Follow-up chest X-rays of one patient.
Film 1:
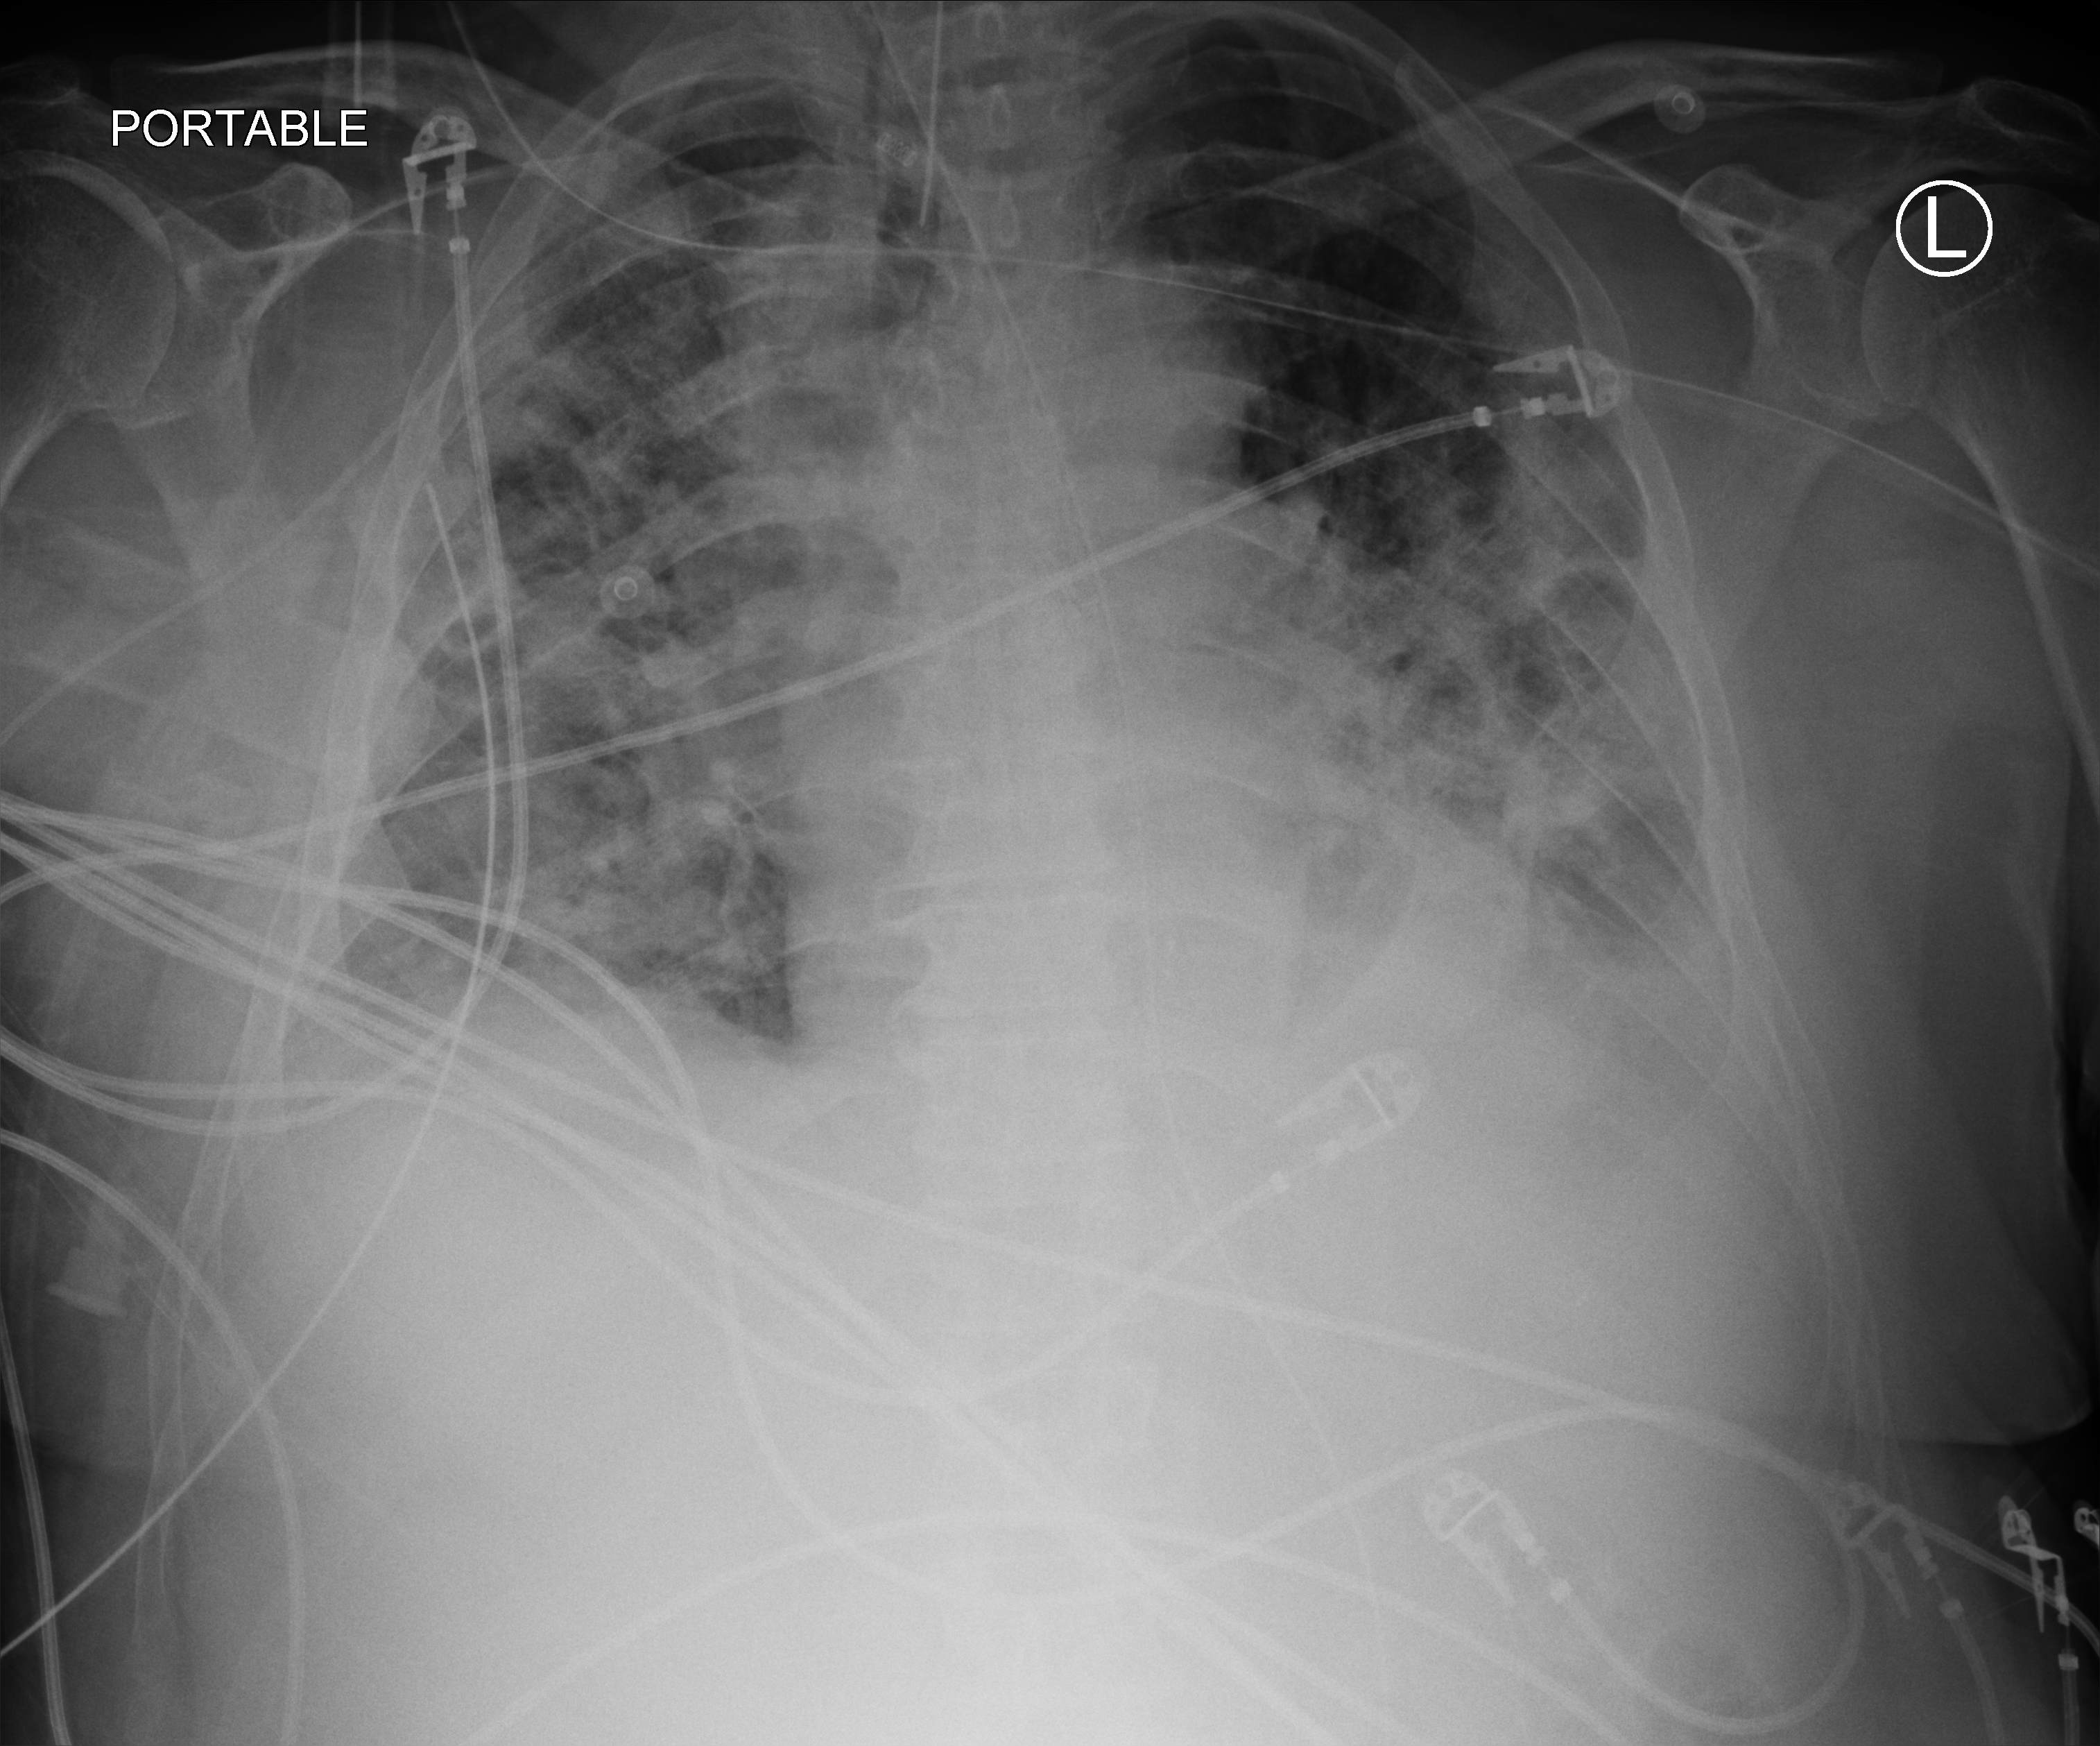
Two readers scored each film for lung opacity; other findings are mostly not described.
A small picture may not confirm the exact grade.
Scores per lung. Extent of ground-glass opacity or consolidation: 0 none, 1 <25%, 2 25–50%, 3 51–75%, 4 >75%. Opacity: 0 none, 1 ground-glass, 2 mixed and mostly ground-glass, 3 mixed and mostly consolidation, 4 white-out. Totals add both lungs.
Reader 1: extent right 4, left 3 (total 7); opacity right 3, left 3 (total 6).
Reader 2: extent right 4, left 3 (total 7); opacity right 3, left 3 (total 6).
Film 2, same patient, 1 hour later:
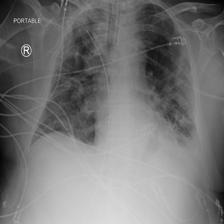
Reader 1: extent right 3, left 3 (total 6); opacity right 2, left 2 (total 4).
Reader 2: extent right 3, left 3 (total 6); opacity right 3, left 2 (total 5).
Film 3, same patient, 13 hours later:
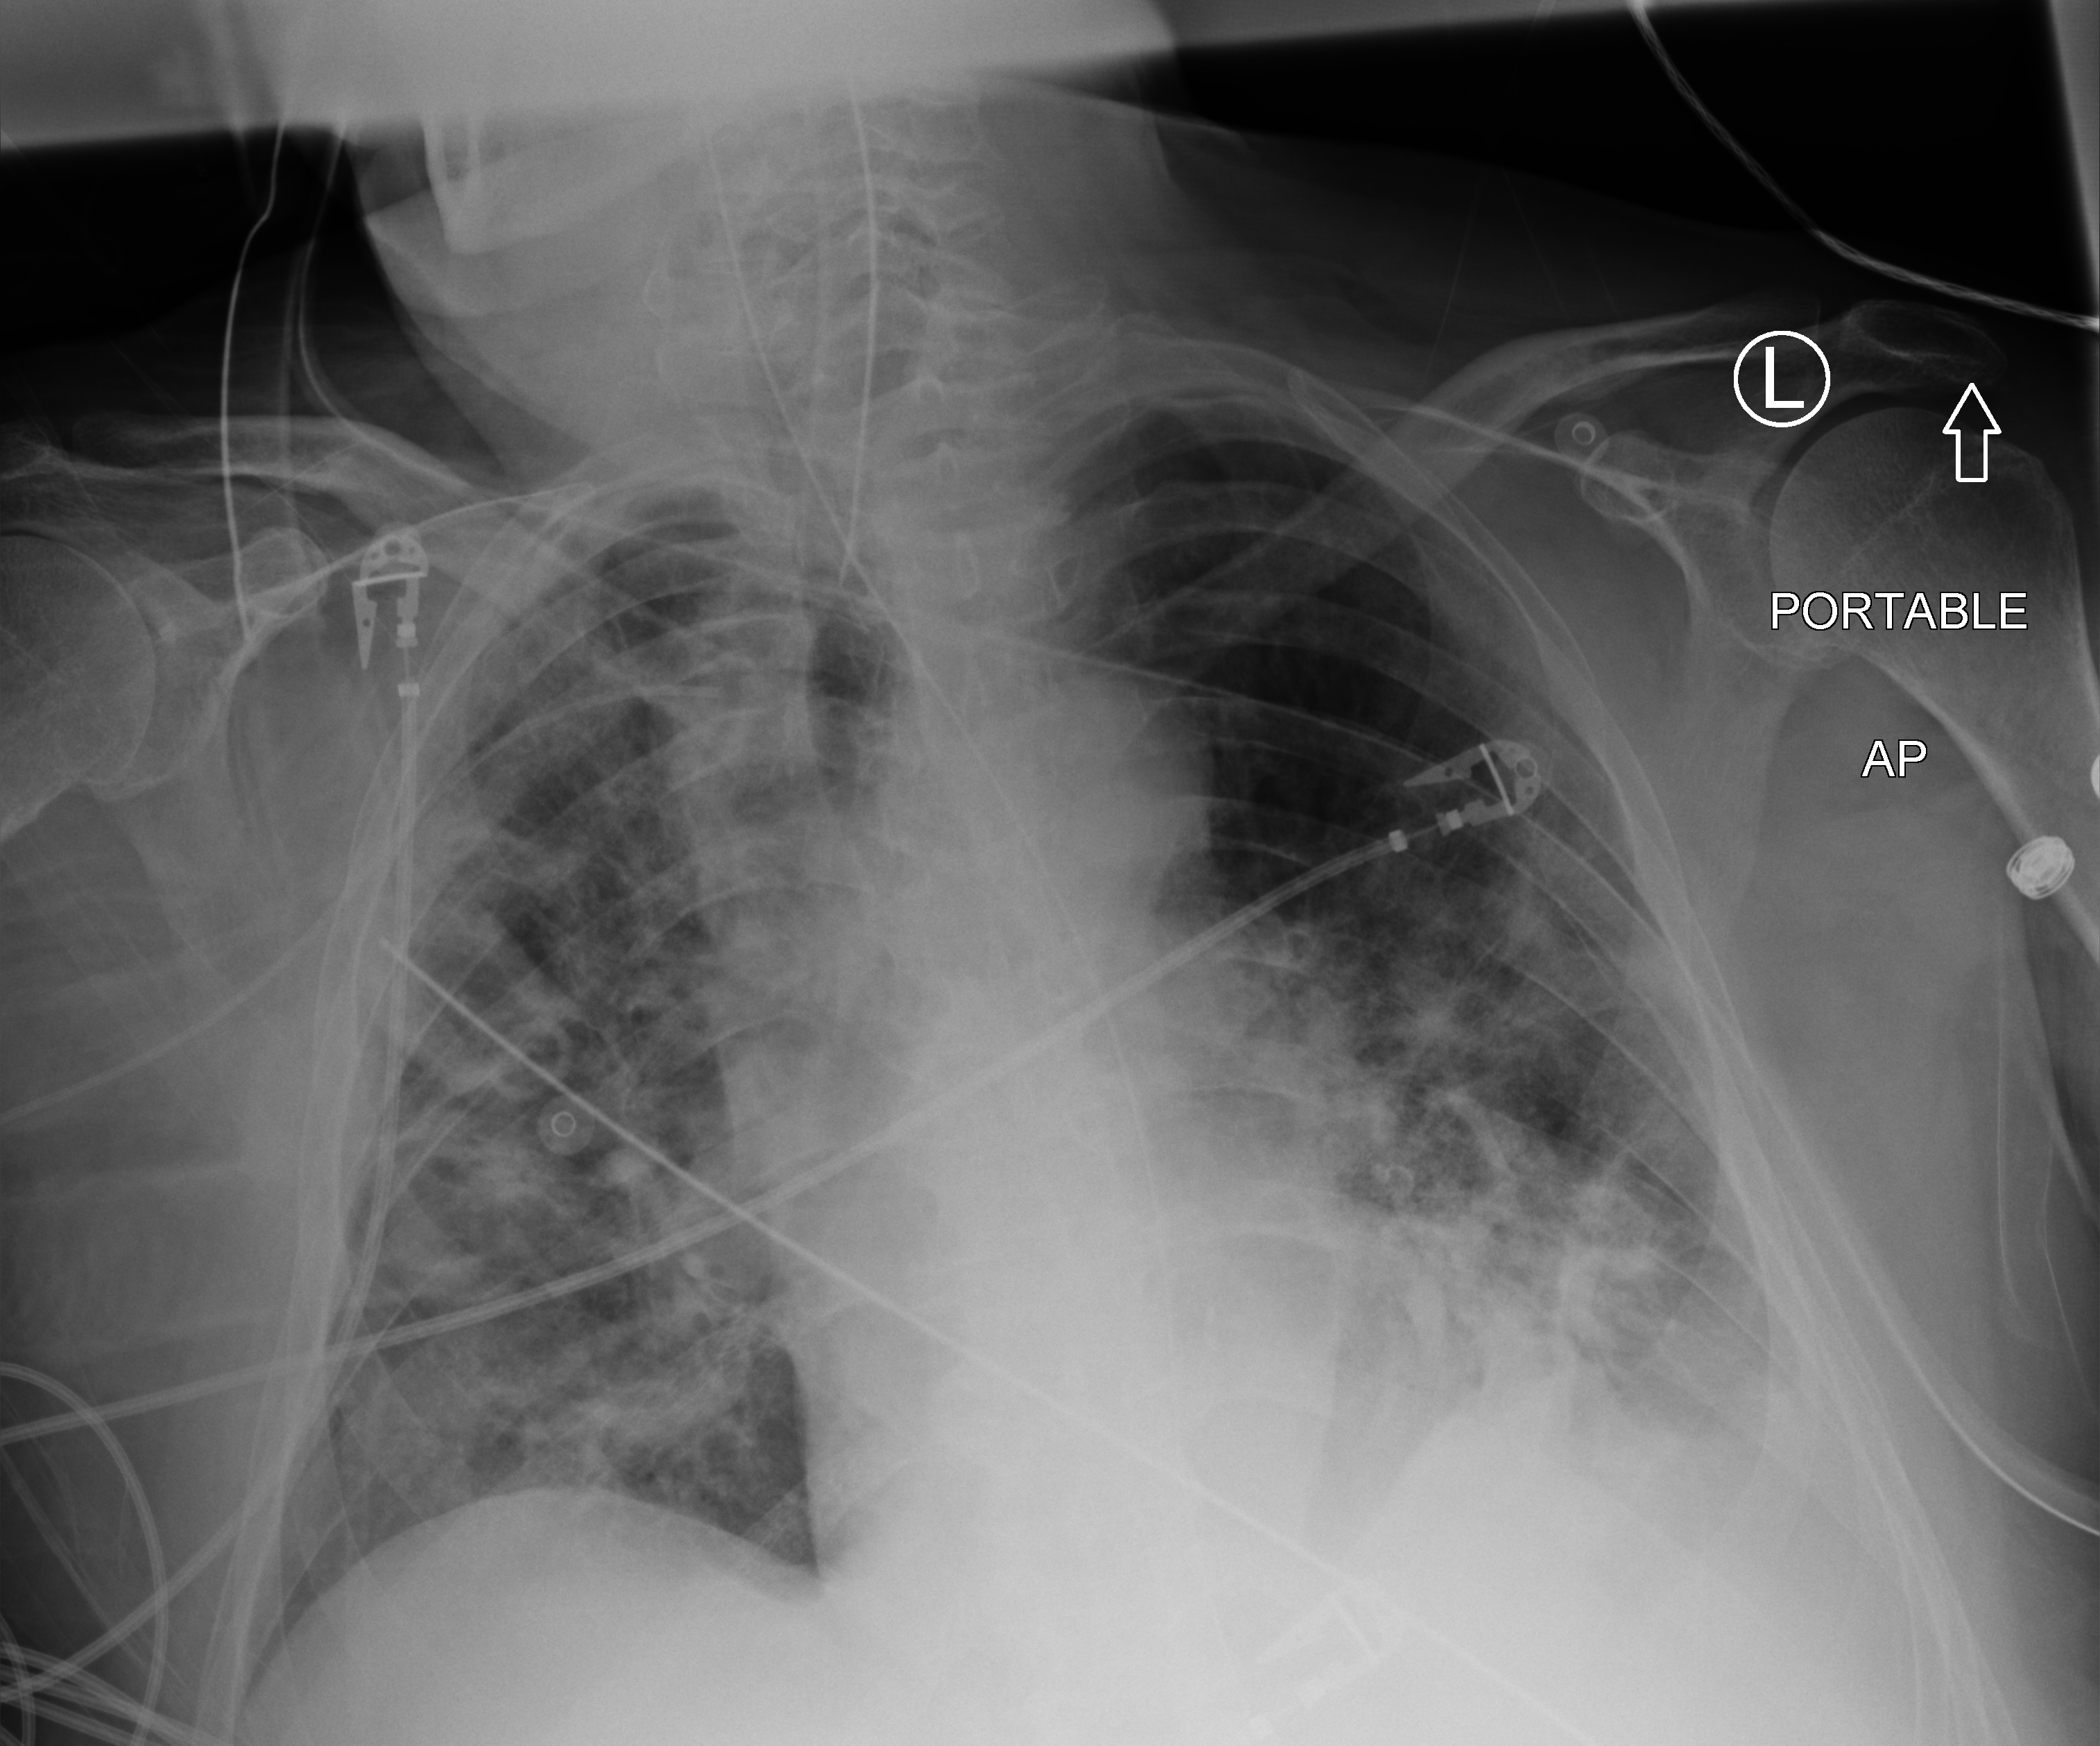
Reader 1: extent right 4, left 3 (total 7); opacity right 3, left 3 (total 6).
Reader 2: extent right 4, left 3 (total 7); opacity right 3, left 3 (total 6).
The first and last films have the same mean total extent, 7 of 8.